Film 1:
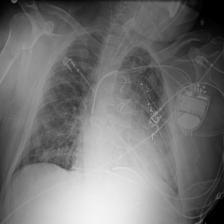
Frontal chest radiograph.
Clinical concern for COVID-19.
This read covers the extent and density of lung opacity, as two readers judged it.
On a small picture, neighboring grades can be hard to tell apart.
Right lung: one reader saw ground-glass opacity, involving over 75%; the other saw mixed opacity, mostly ground-glass, involving over 75%. Left lung: one reader saw ground-glass opacity, involving 51–75%; the other saw mixed opacity, mostly ground-glass, involving over 75%.
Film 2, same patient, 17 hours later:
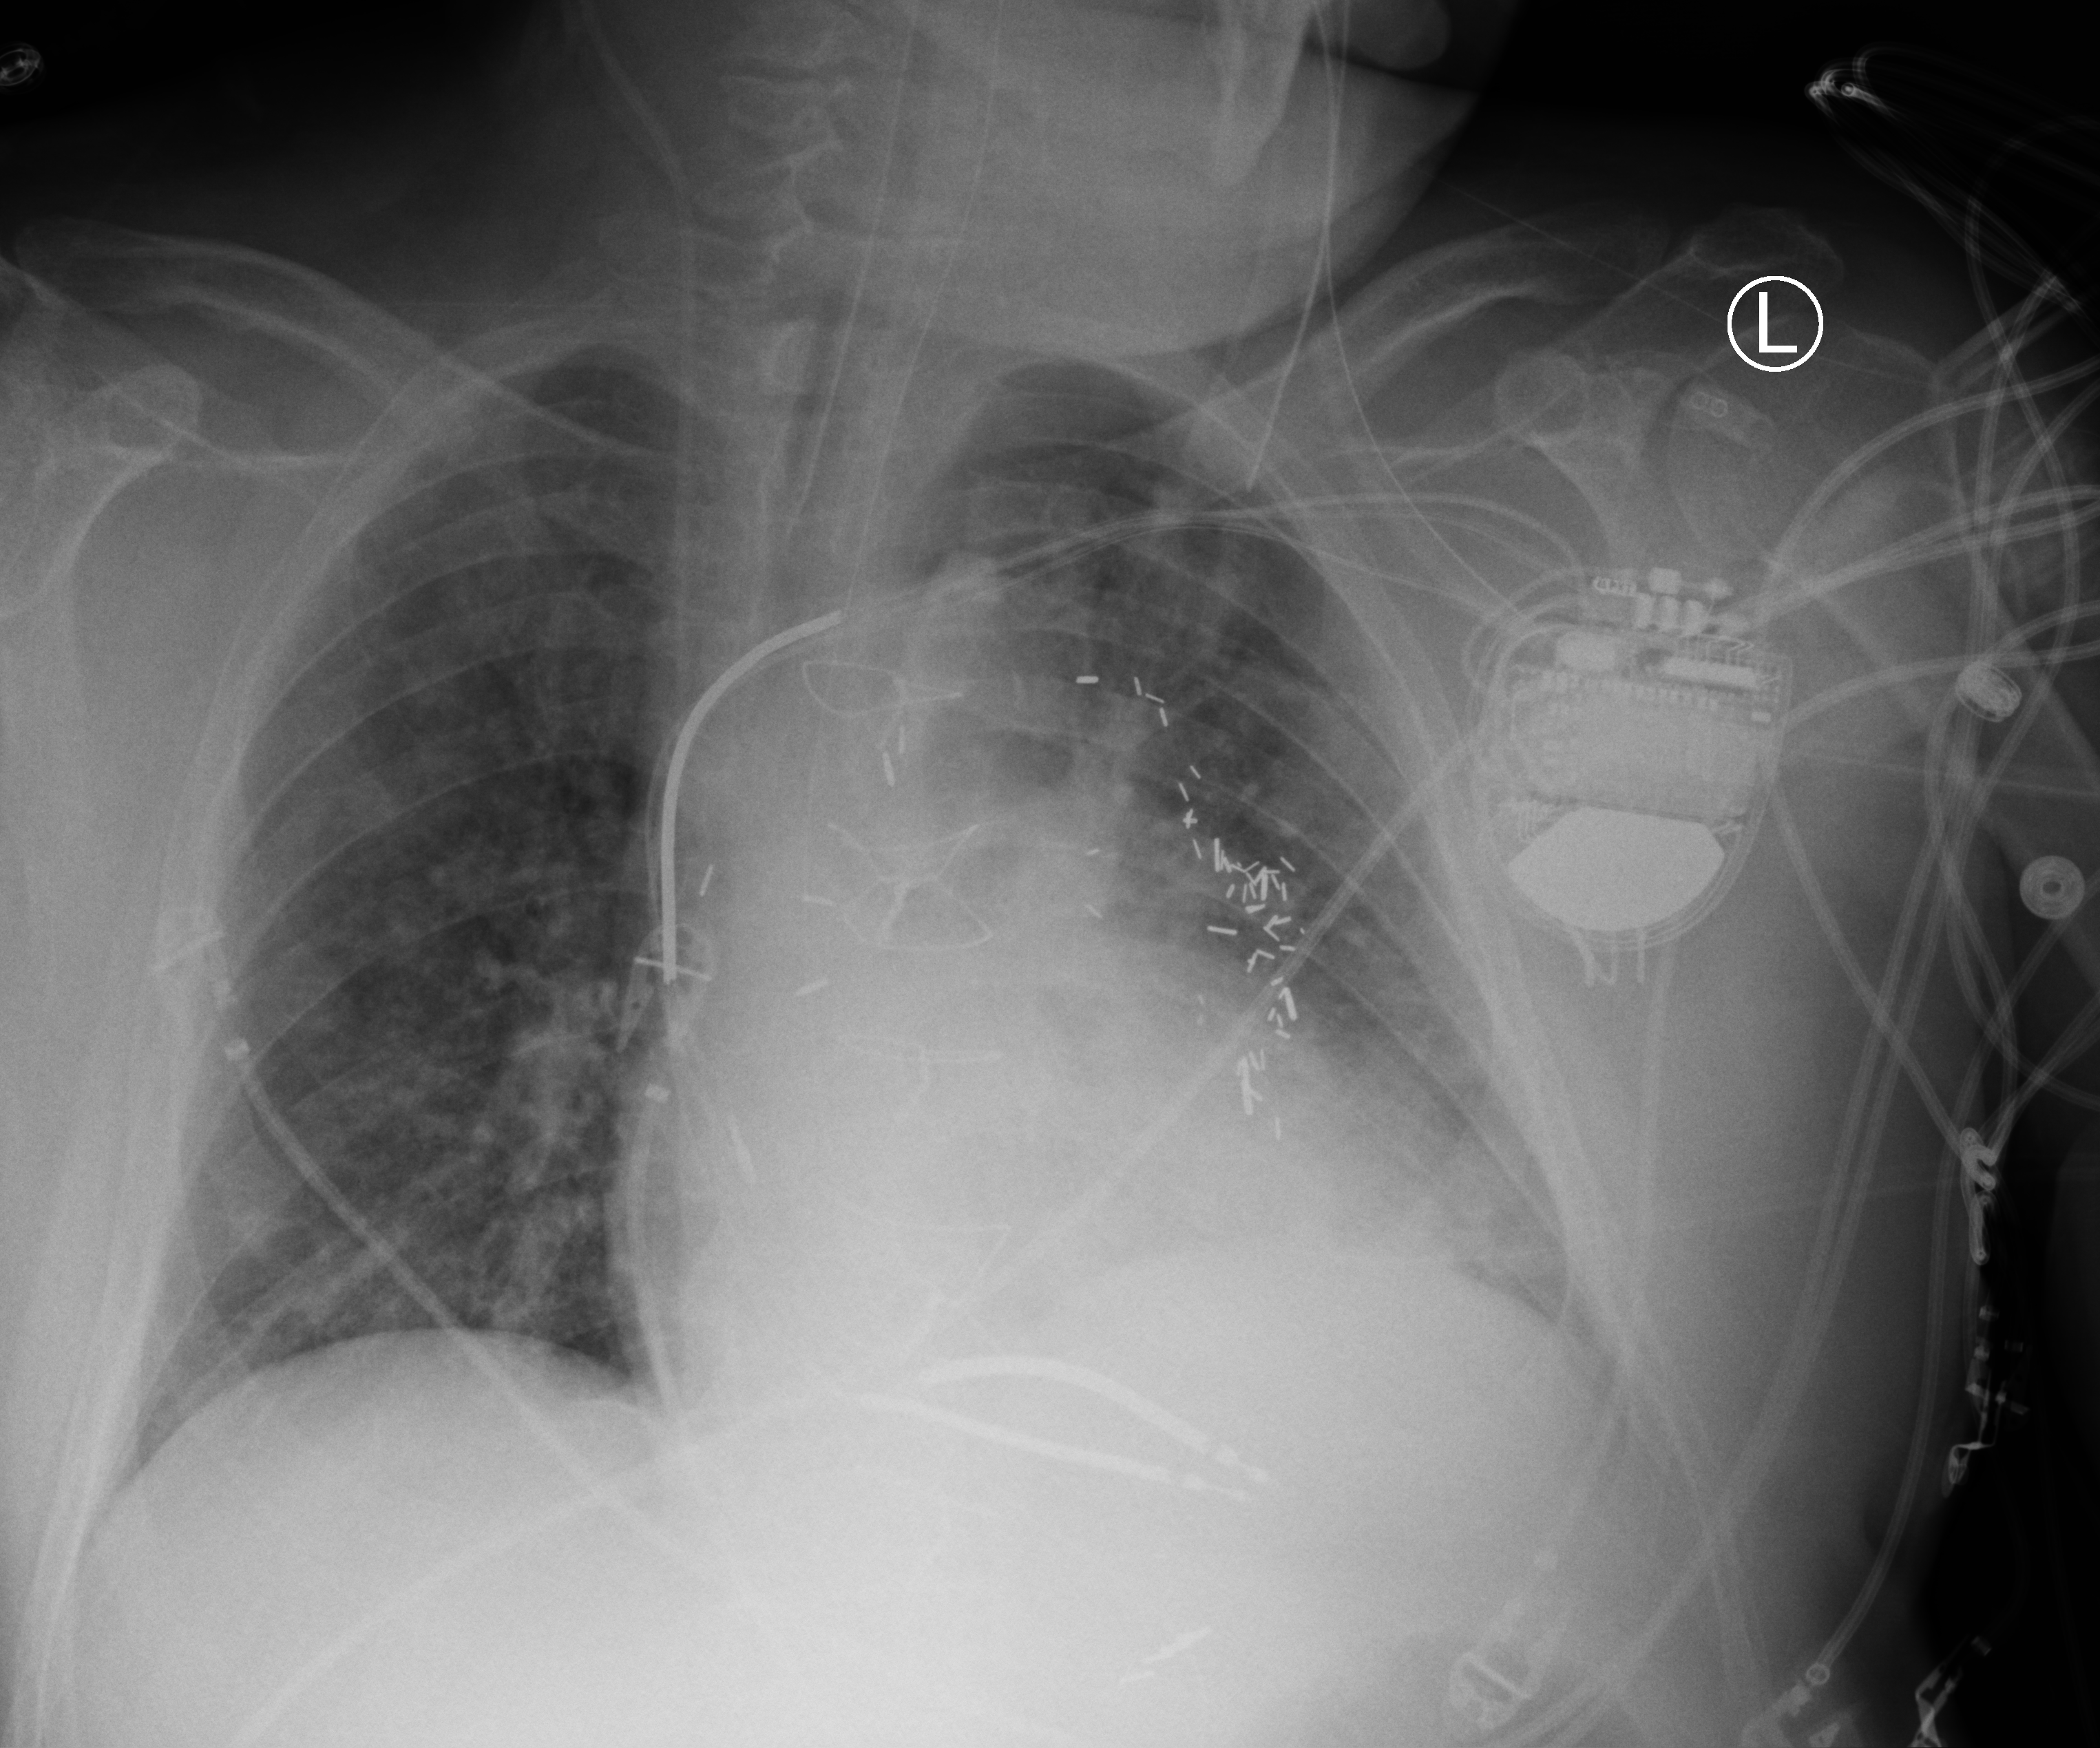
Right lung: one reader saw ground-glass opacity, involving 25–50%; the other saw mixed opacity, mostly ground-glass, involving under 25%. Left lung: one reader saw ground-glass opacity, involving 25–50%; the other saw mixed opacity, mostly ground-glass, involving 51–75%.
Mean total extent fell from 7.5 of 8 on the first film to 4 on the last.